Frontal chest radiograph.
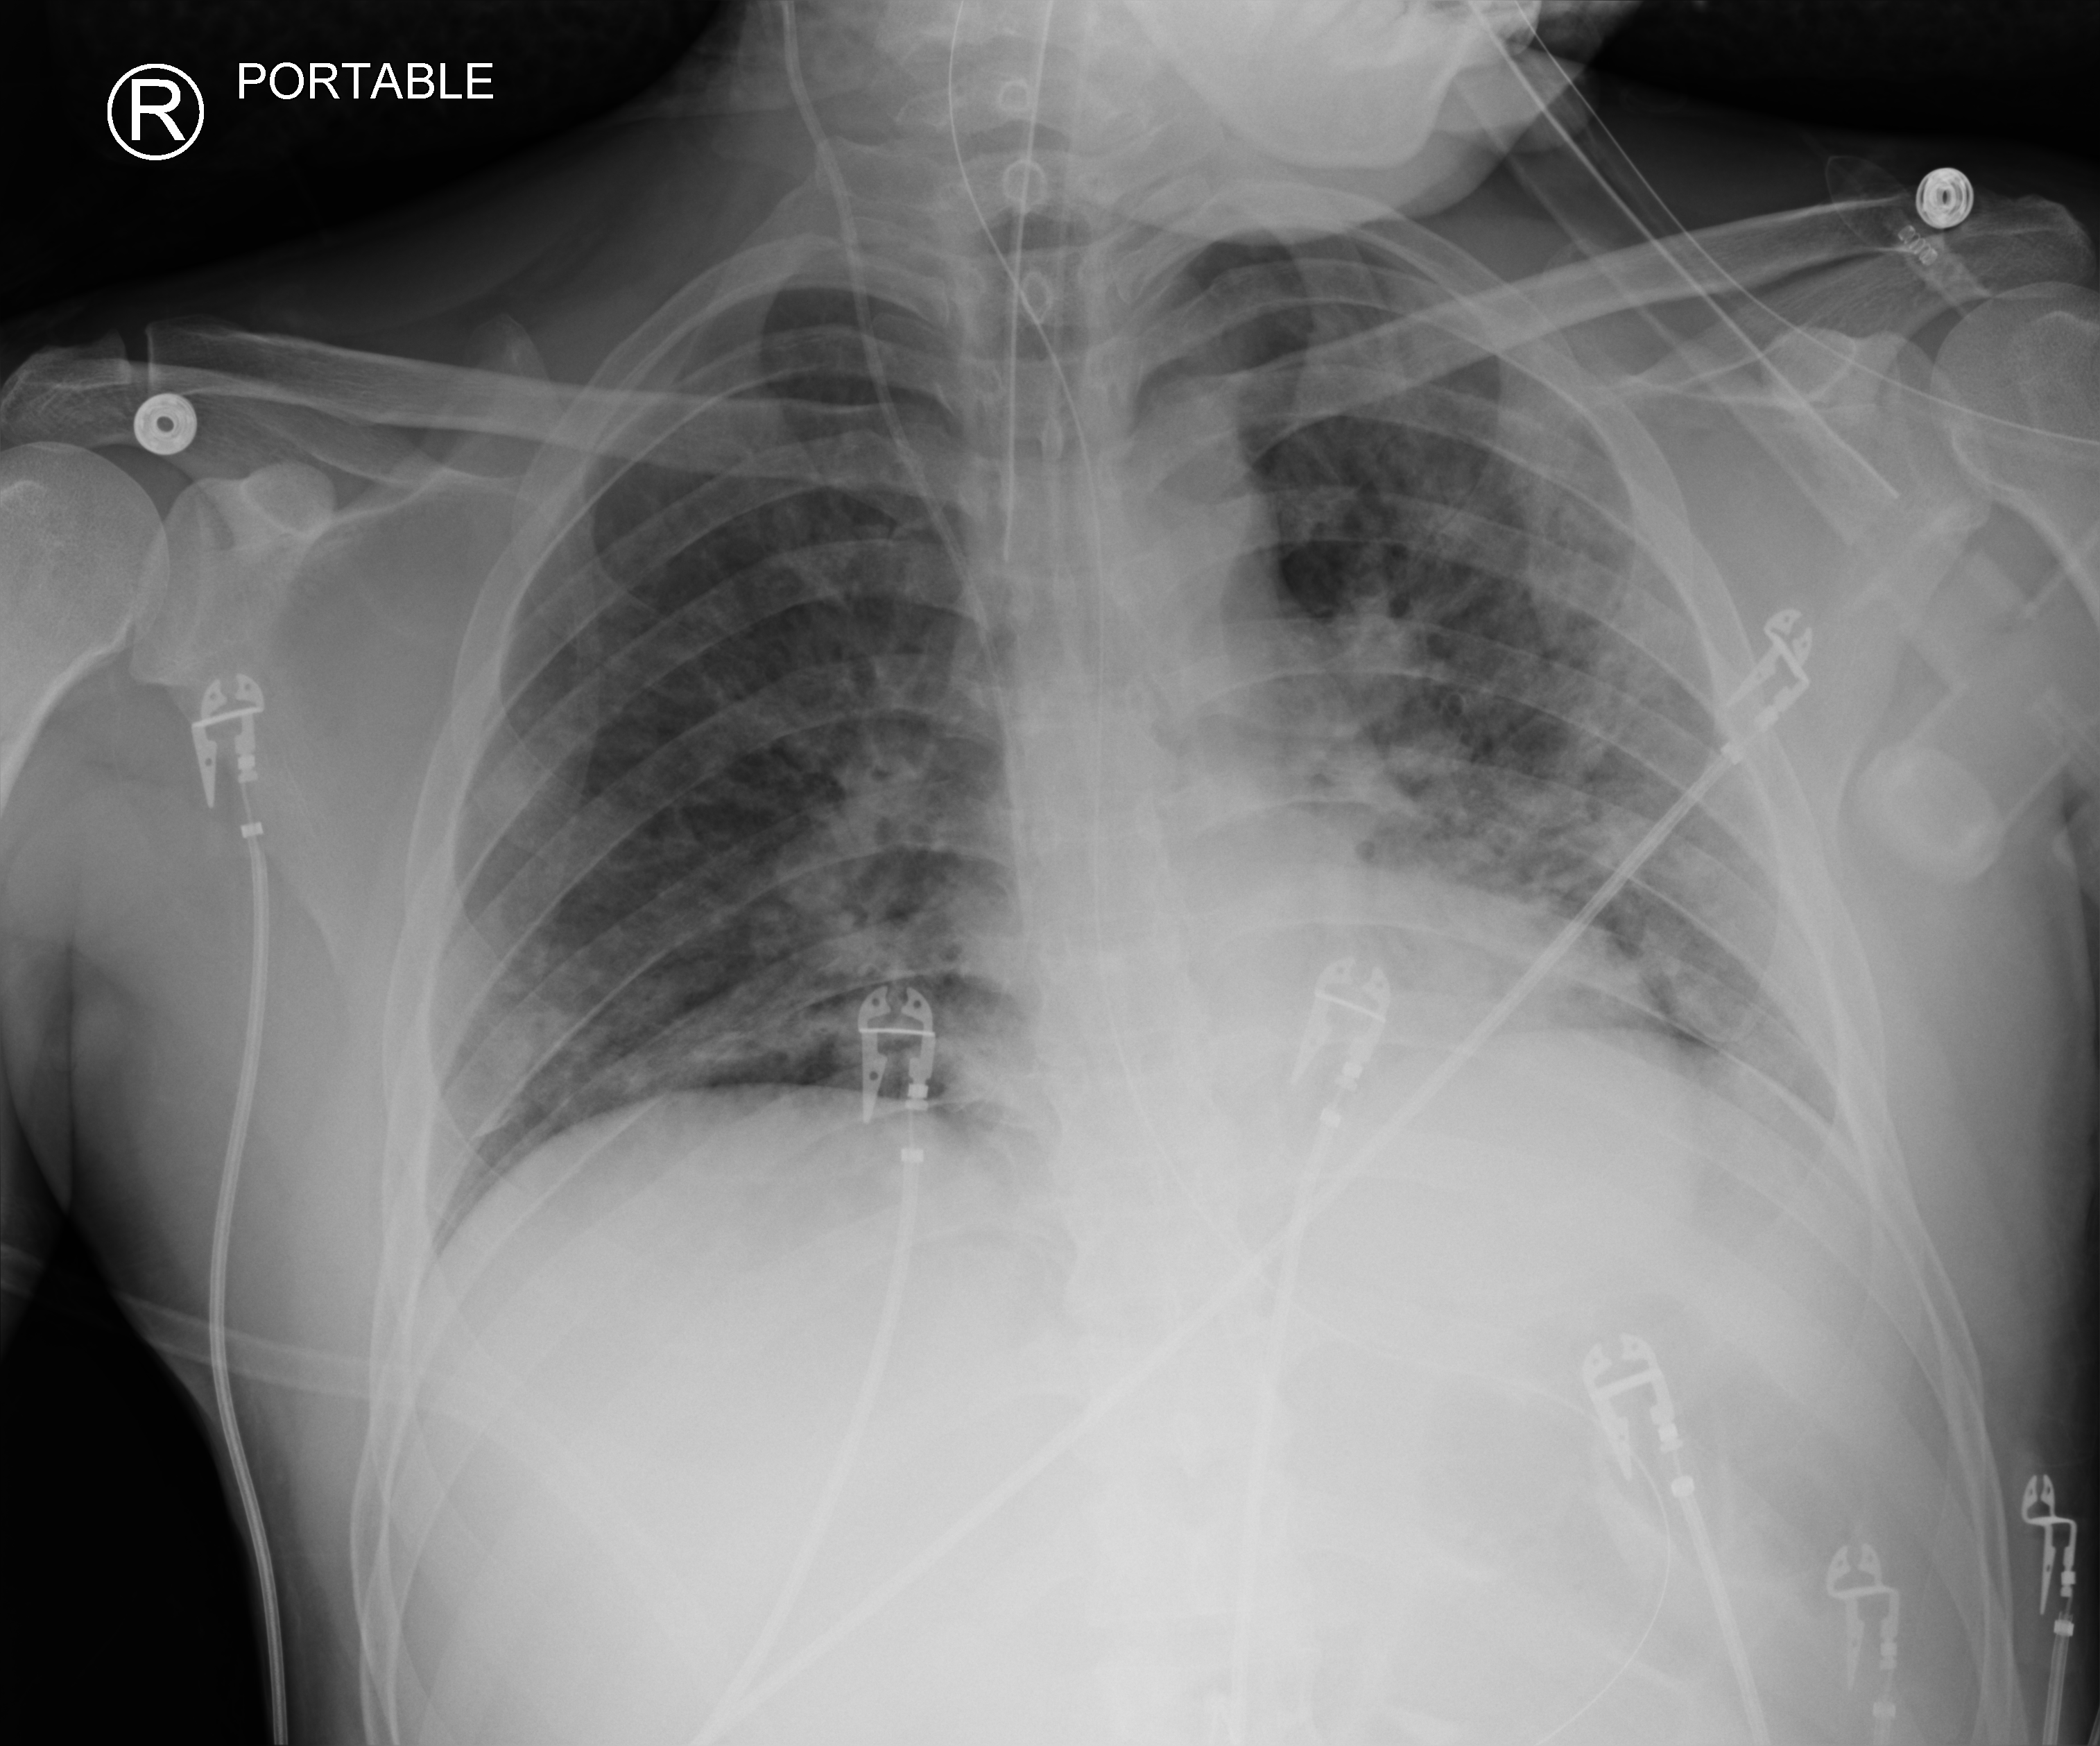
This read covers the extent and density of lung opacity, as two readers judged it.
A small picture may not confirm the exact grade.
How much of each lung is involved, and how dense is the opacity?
Right lung: one reader saw ground-glass opacity, involving 25–50%; the other saw mixed opacity, mostly ground-glass, involving under 25%. Left lung: one reader saw ground-glass opacity, involving 51–75%; the other saw mixed opacity, mostly ground-glass, involving over 75%.